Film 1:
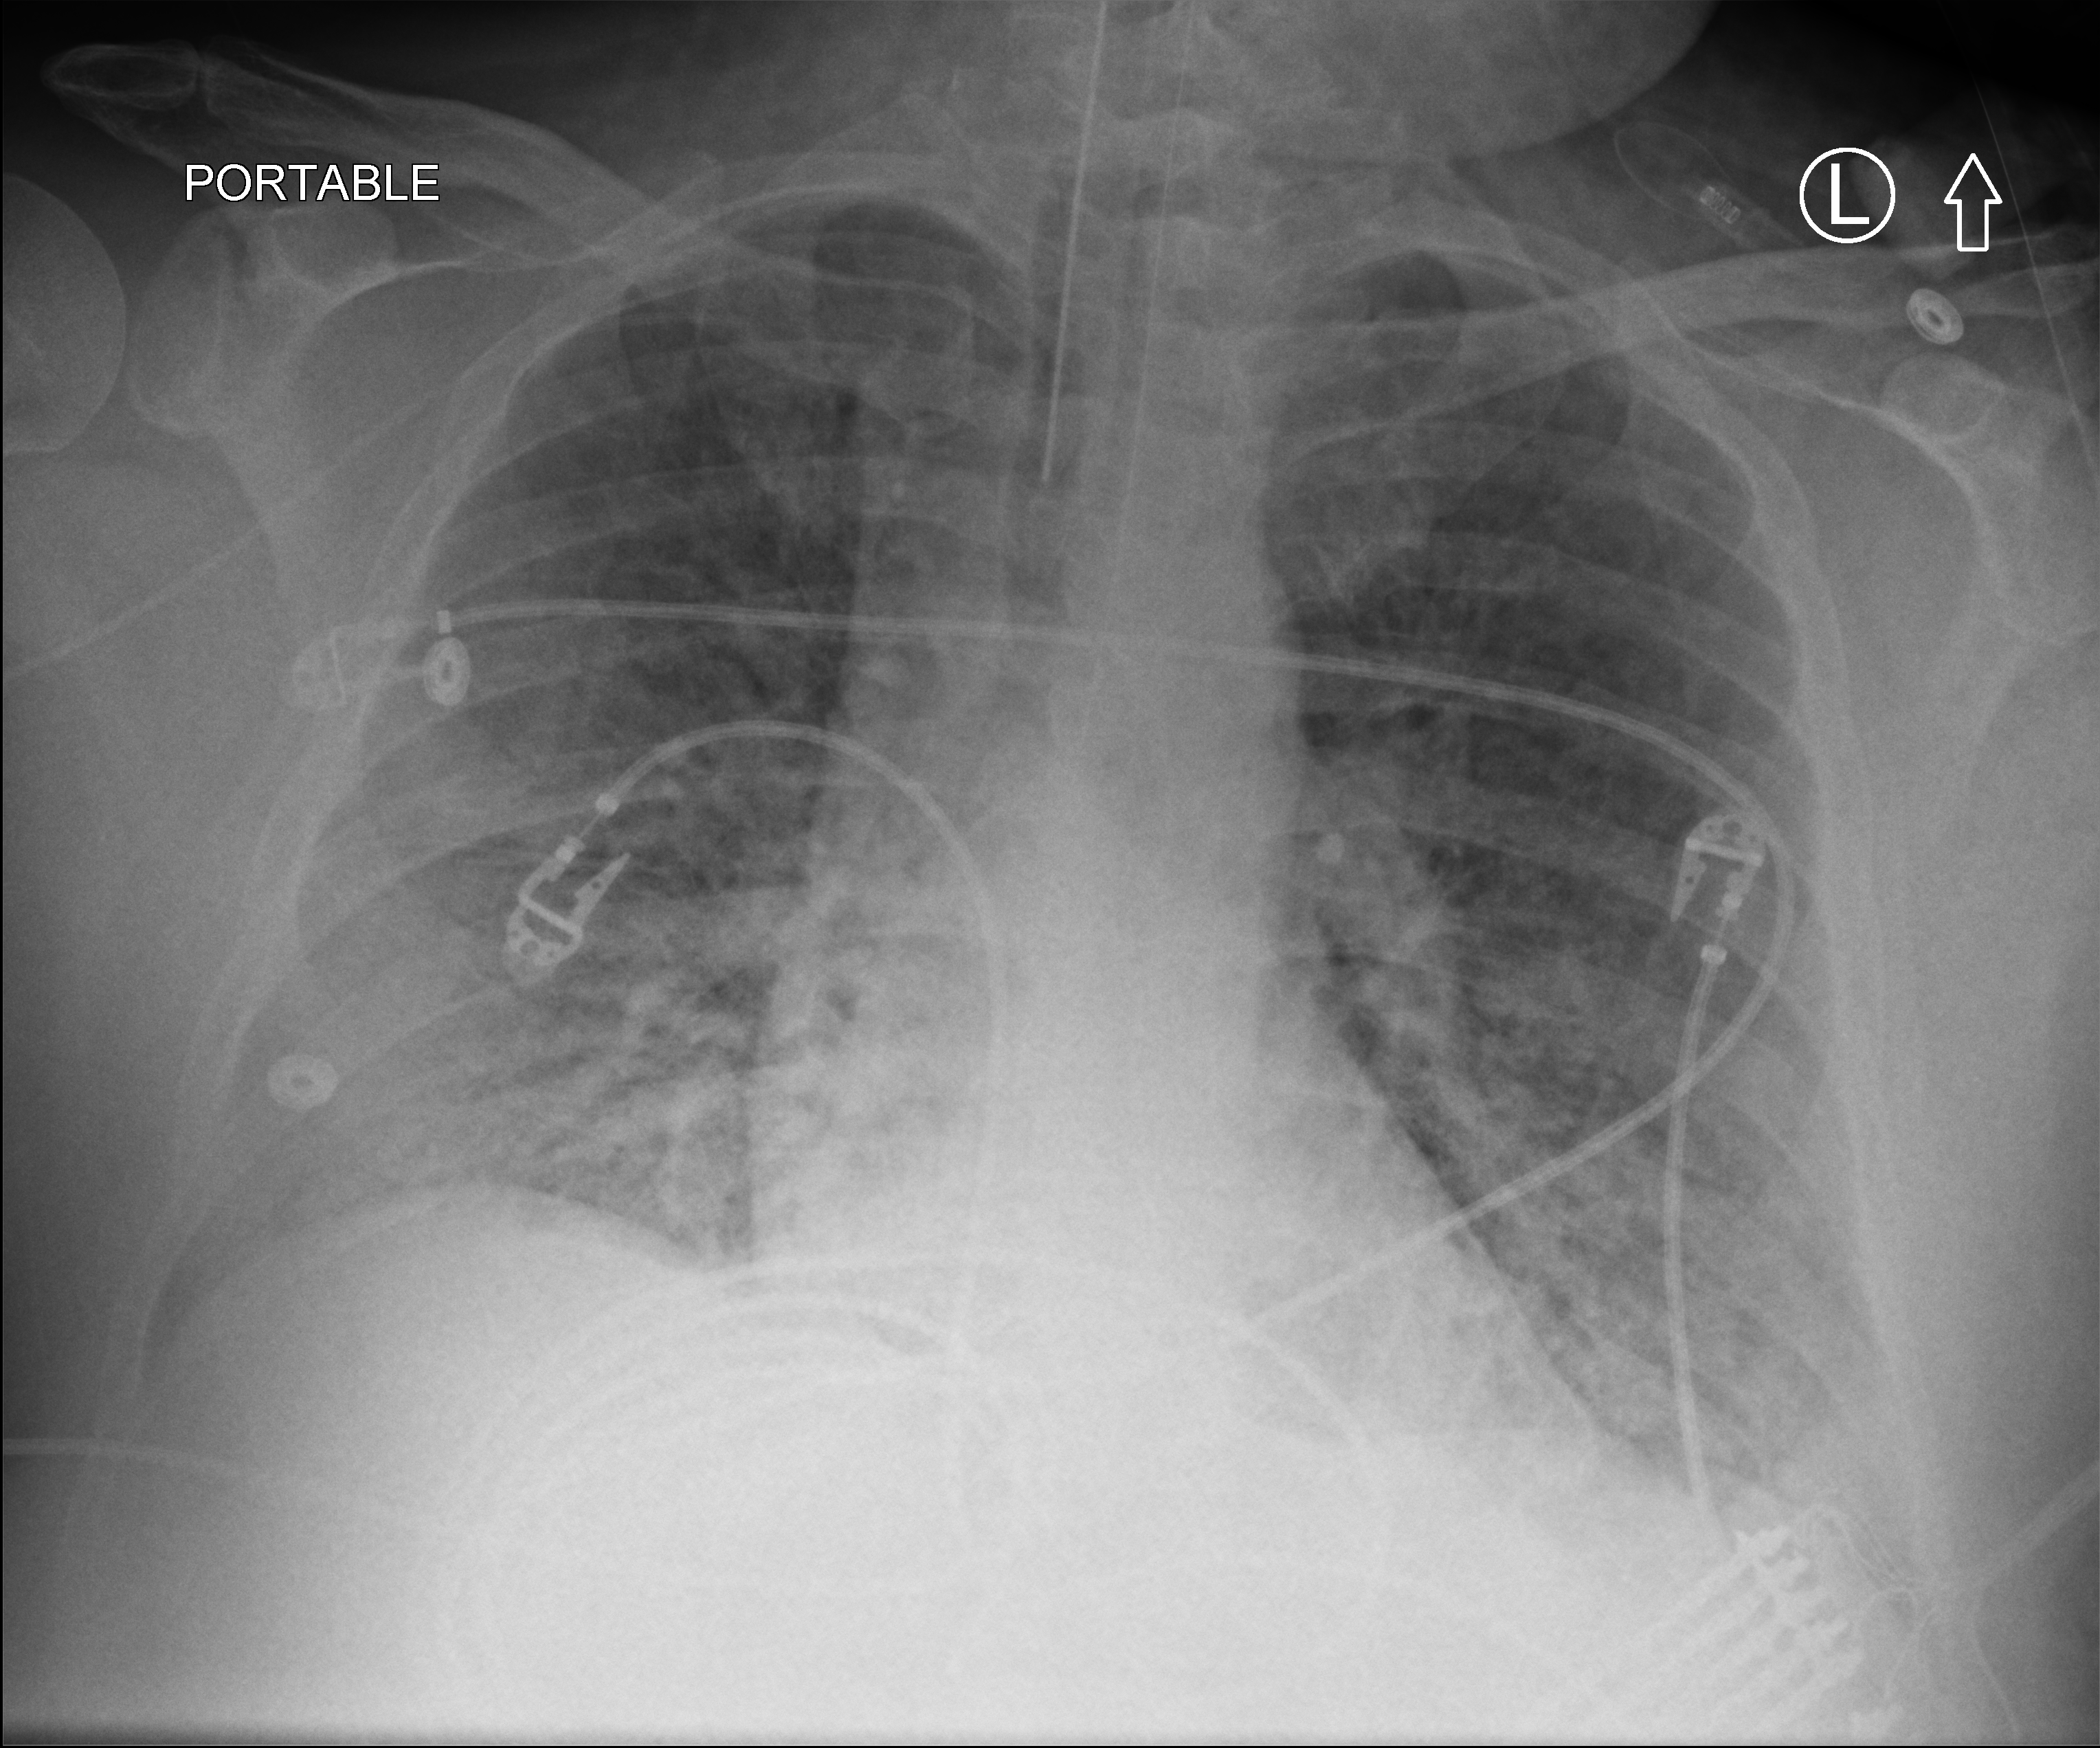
Chest X-ray, frontal view.
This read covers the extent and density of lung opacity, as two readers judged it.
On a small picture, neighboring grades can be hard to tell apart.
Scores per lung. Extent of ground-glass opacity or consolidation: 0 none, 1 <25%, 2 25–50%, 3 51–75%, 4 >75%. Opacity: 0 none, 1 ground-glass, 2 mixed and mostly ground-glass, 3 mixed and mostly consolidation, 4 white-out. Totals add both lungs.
Reader 1: extent right 3, left 2 (total 5); opacity right 3, left 2 (total 5).
Reader 2: extent right 3, left 3 (total 6); opacity right 2, left 2 (total 4).
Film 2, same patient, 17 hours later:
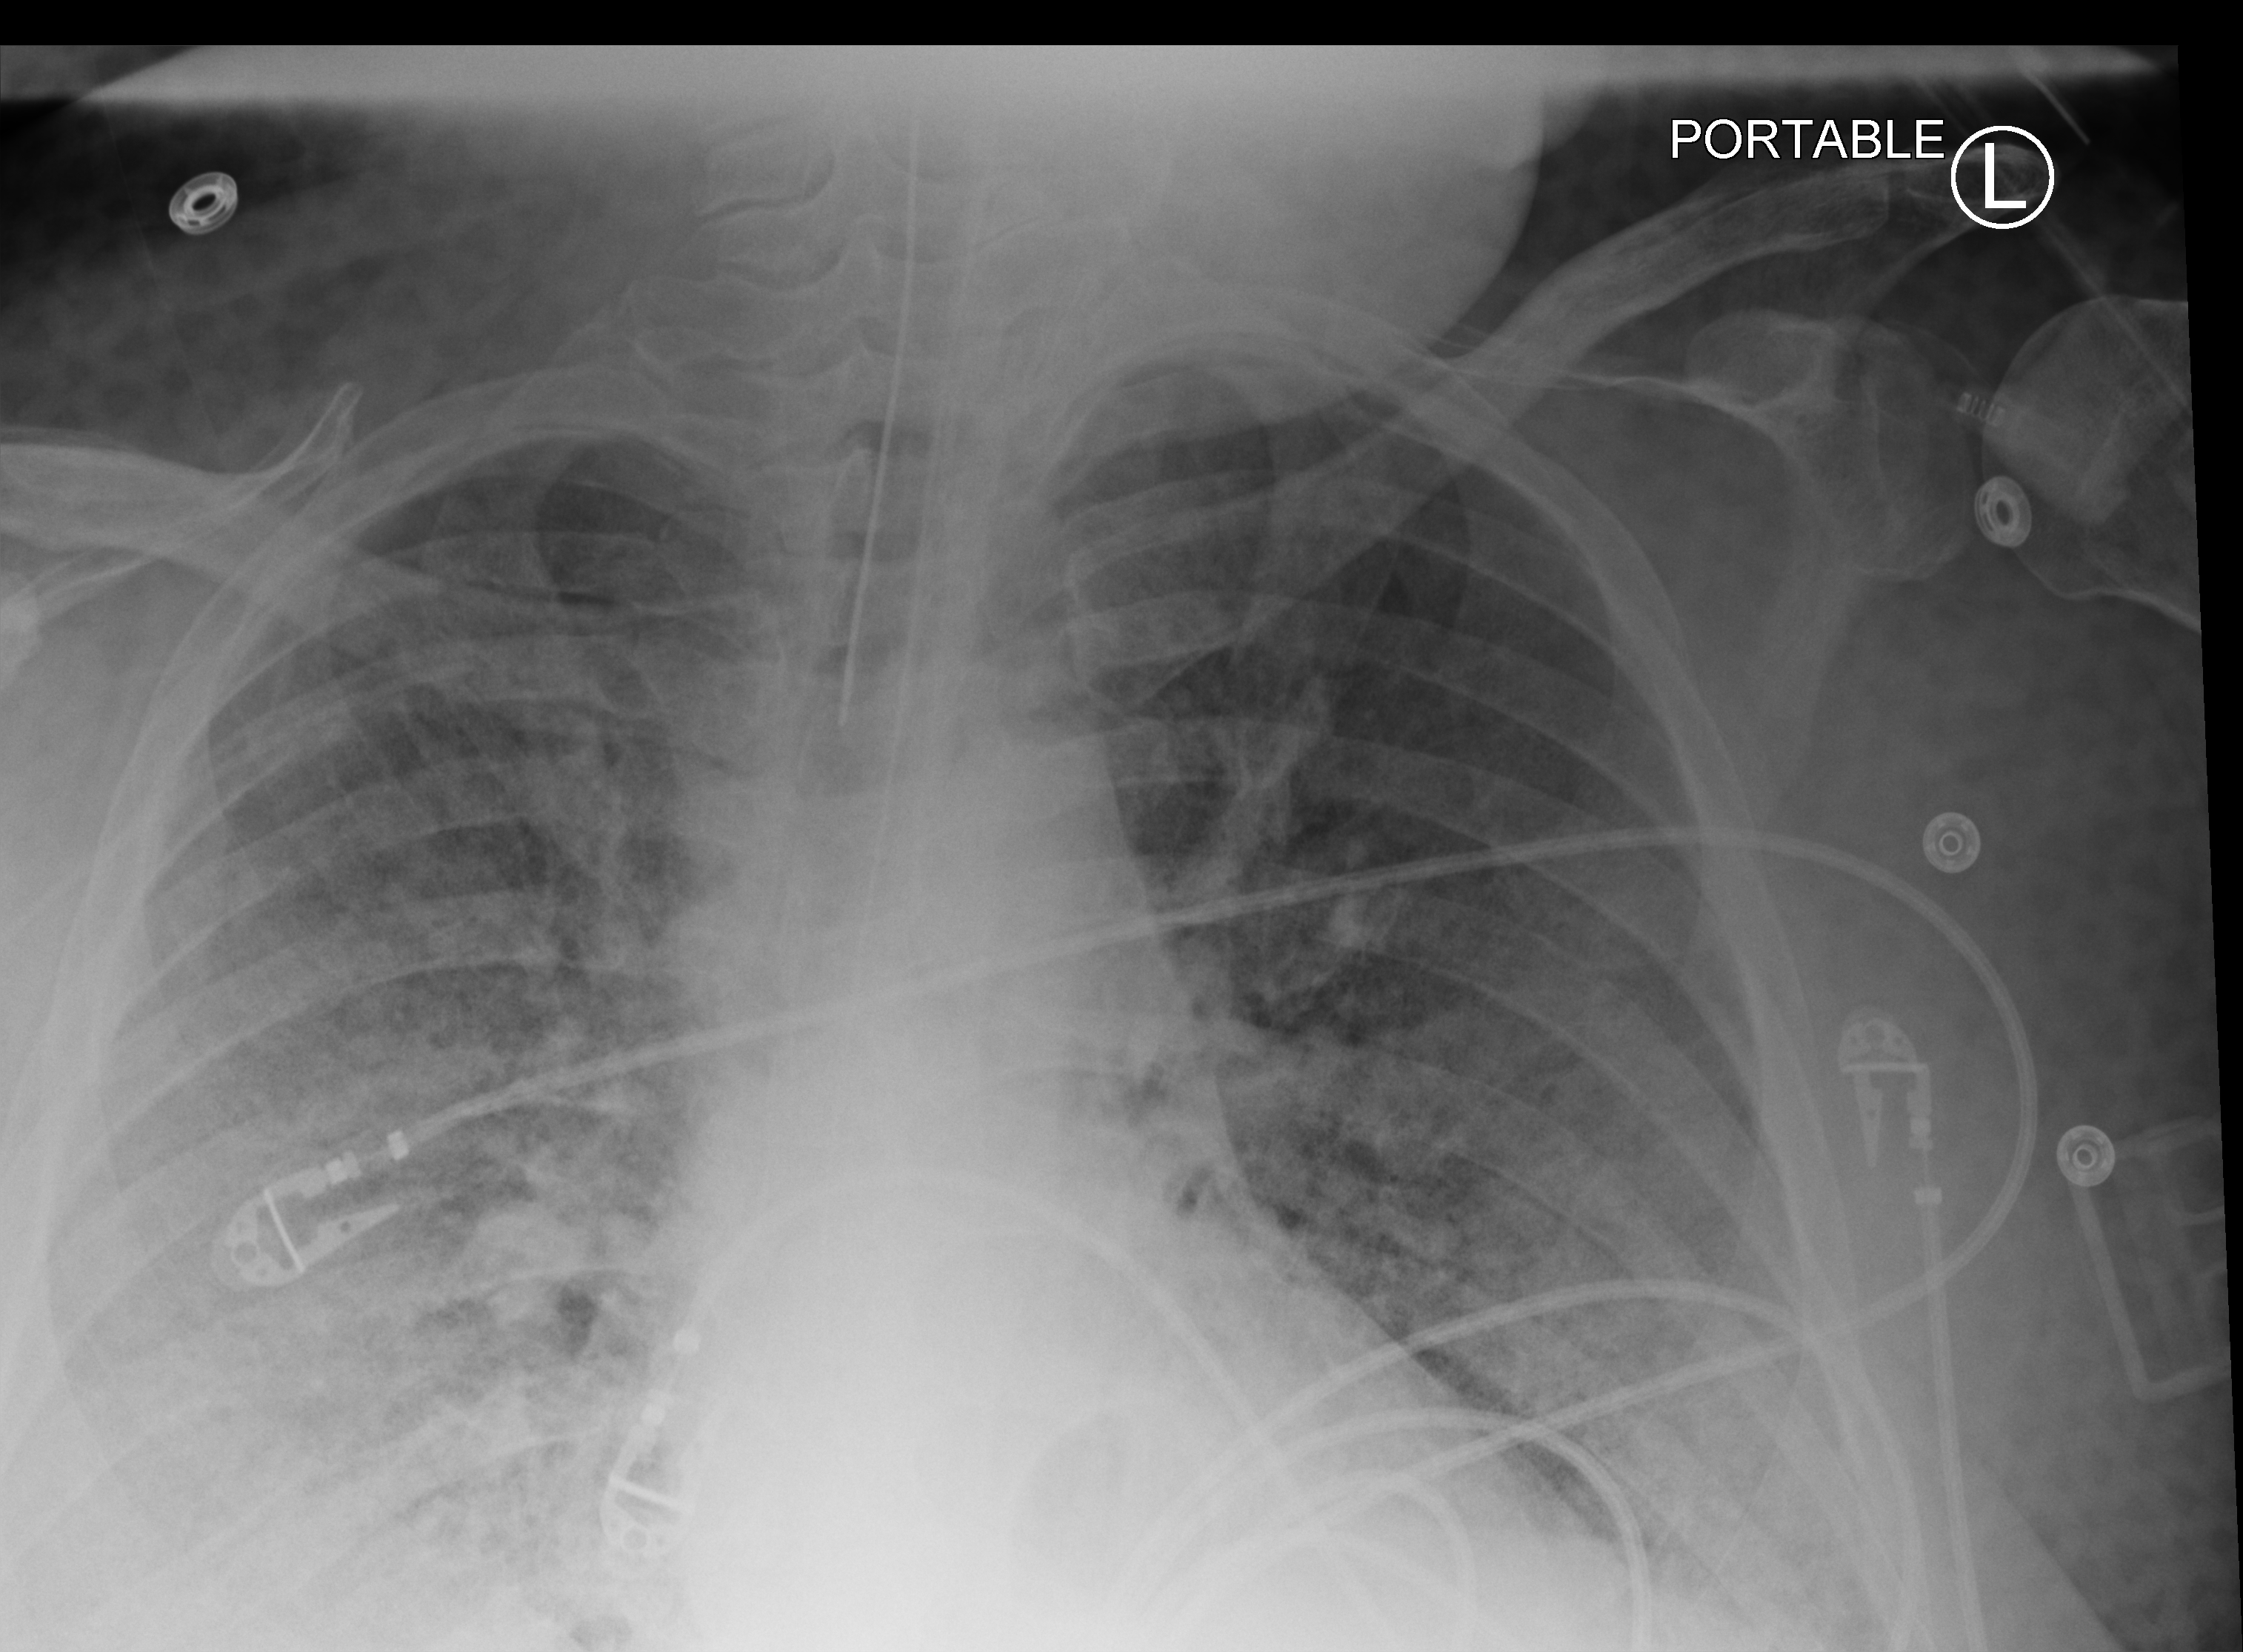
Reader 1: extent right 4, left 3 (total 7); opacity right 3, left 3 (total 6).
Reader 2: extent right 4, left 3 (total 7); opacity right 3, left 3 (total 6).
From the first film to the last, mean total extent rose from 5.5 to 7 of 8.